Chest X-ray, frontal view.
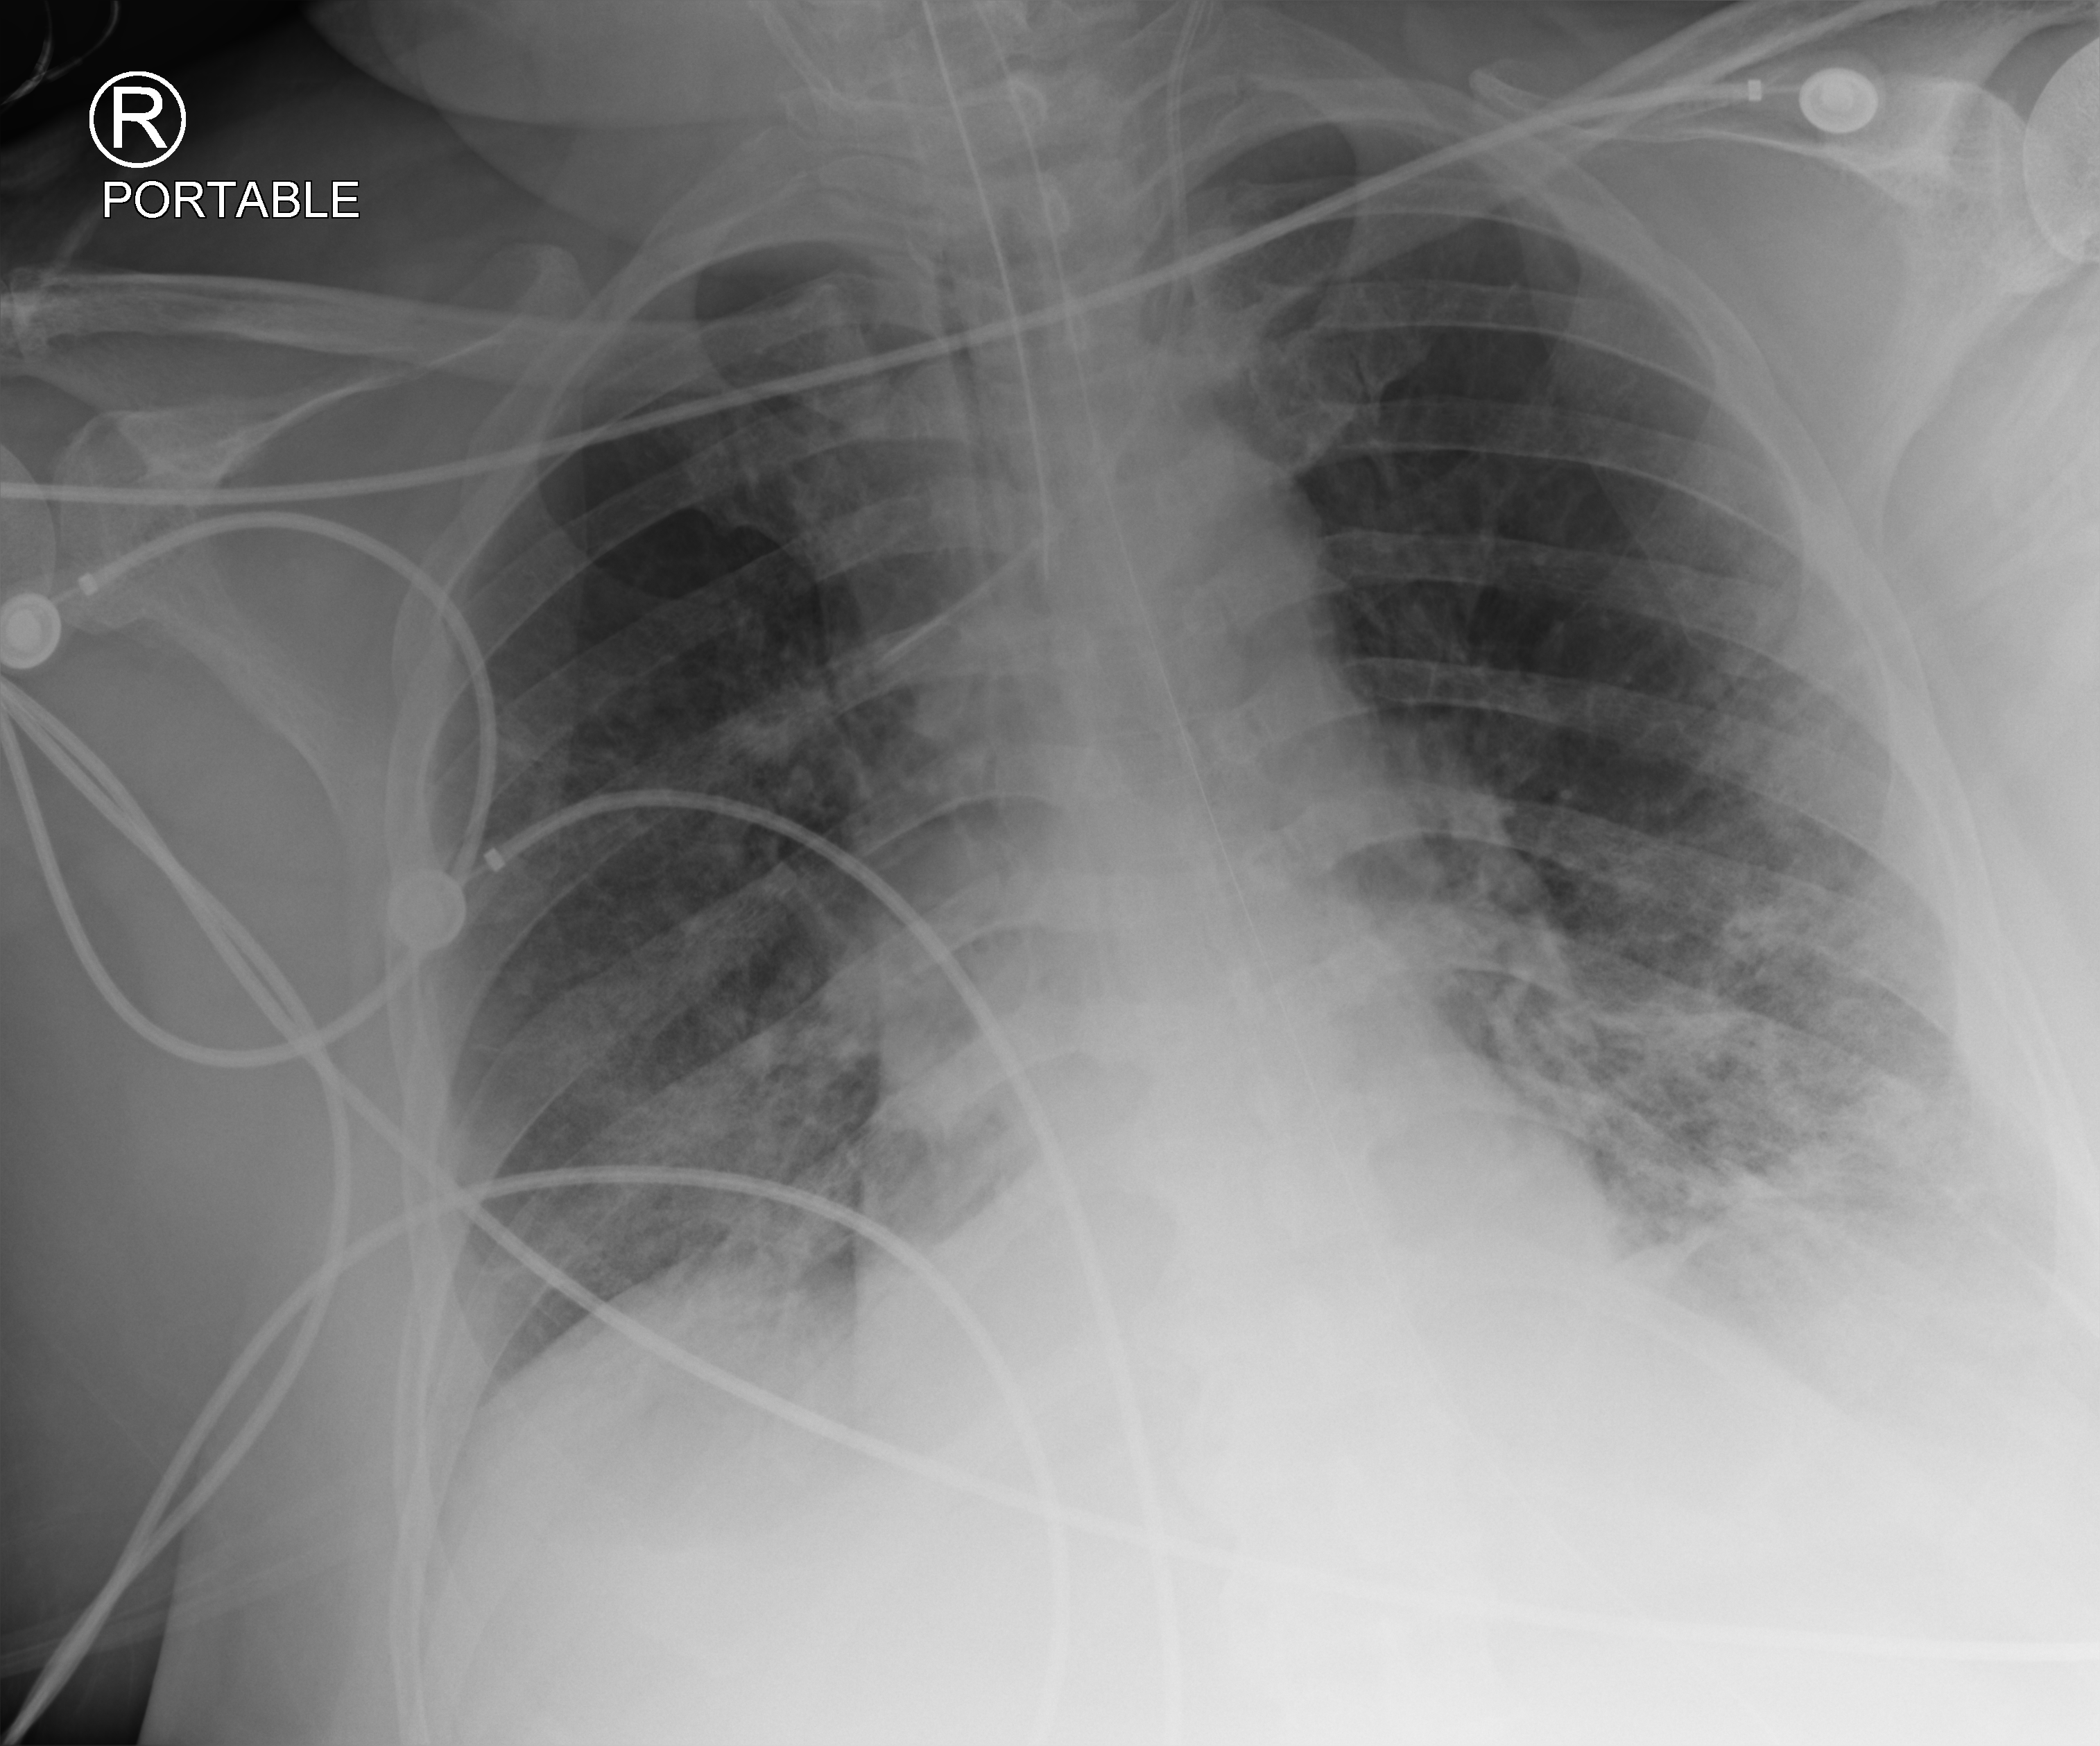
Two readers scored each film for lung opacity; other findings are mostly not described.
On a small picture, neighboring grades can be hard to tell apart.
Right lung: ground-glass opacity, involving 25–75% (readers differ). Left lung: mixed opacity, mostly ground-glass, involving 25–75% (readers differ).